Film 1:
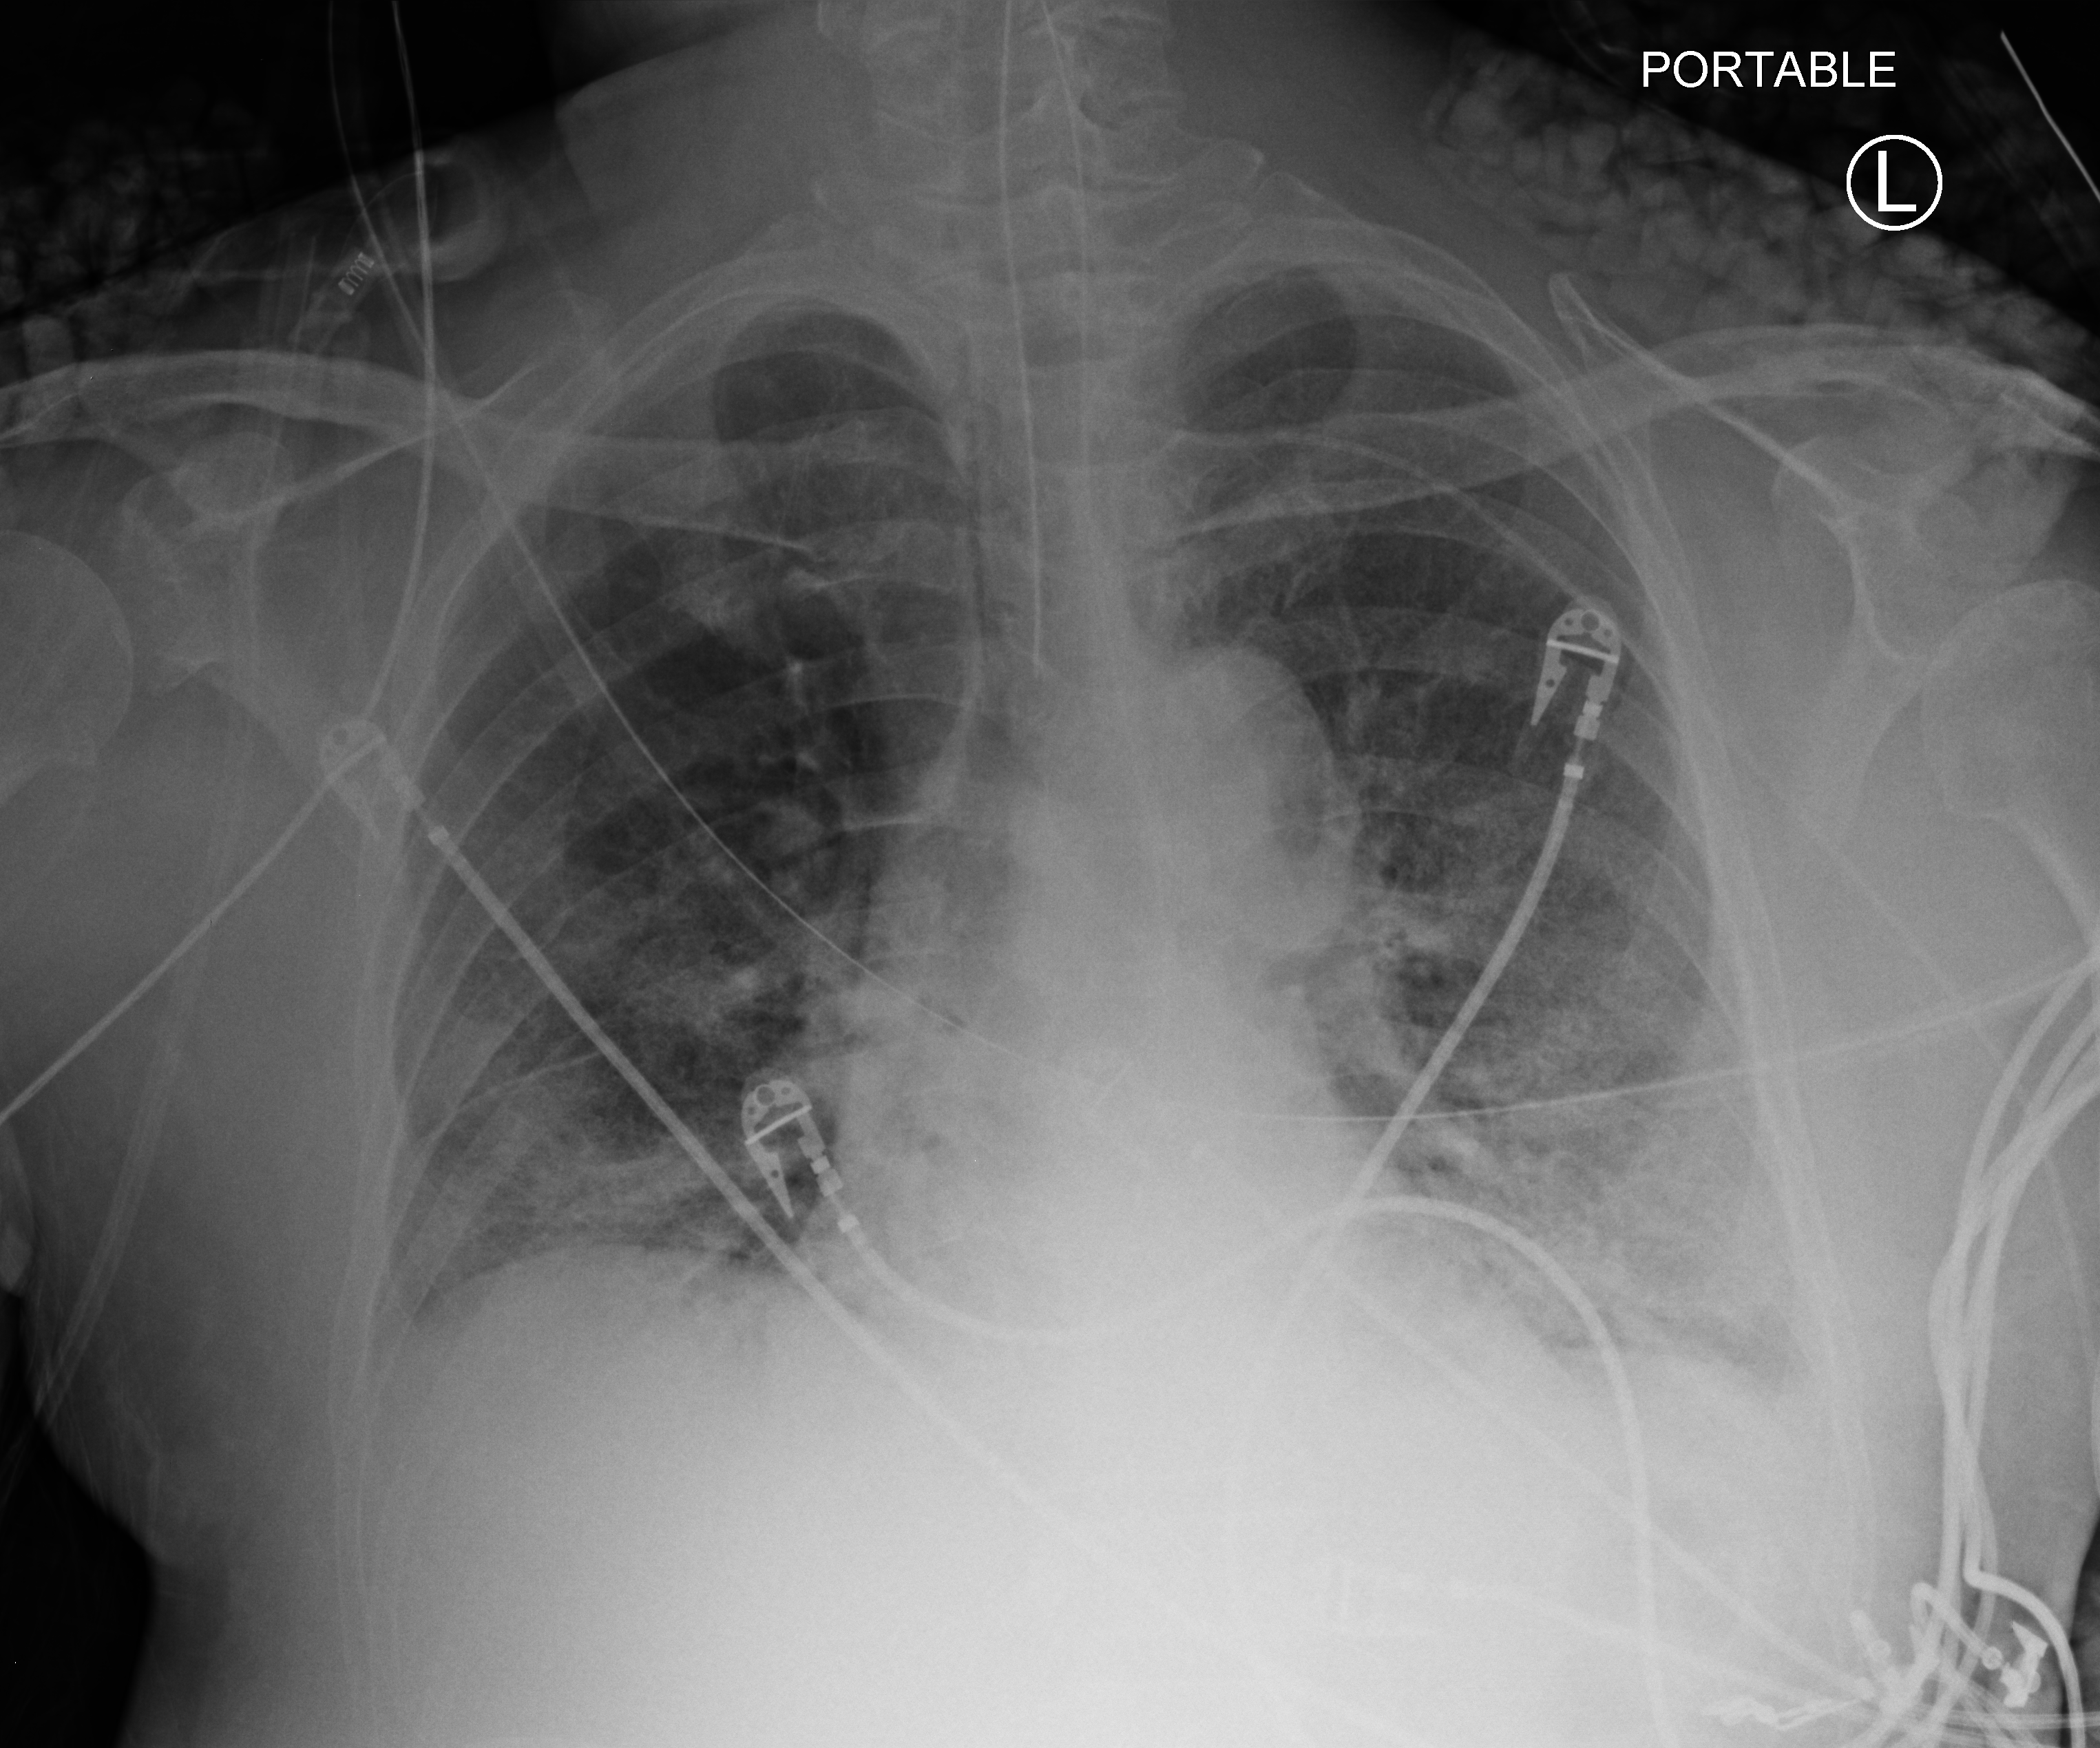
Chest X-ray, frontal view.
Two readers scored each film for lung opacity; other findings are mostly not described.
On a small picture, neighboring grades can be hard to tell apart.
Right lung: ground-glass opacity, involving 25–50%. Left lung: one reader saw ground-glass opacity, involving 51–75%; the other saw mixed opacity, mostly ground-glass, involving 25–50%.
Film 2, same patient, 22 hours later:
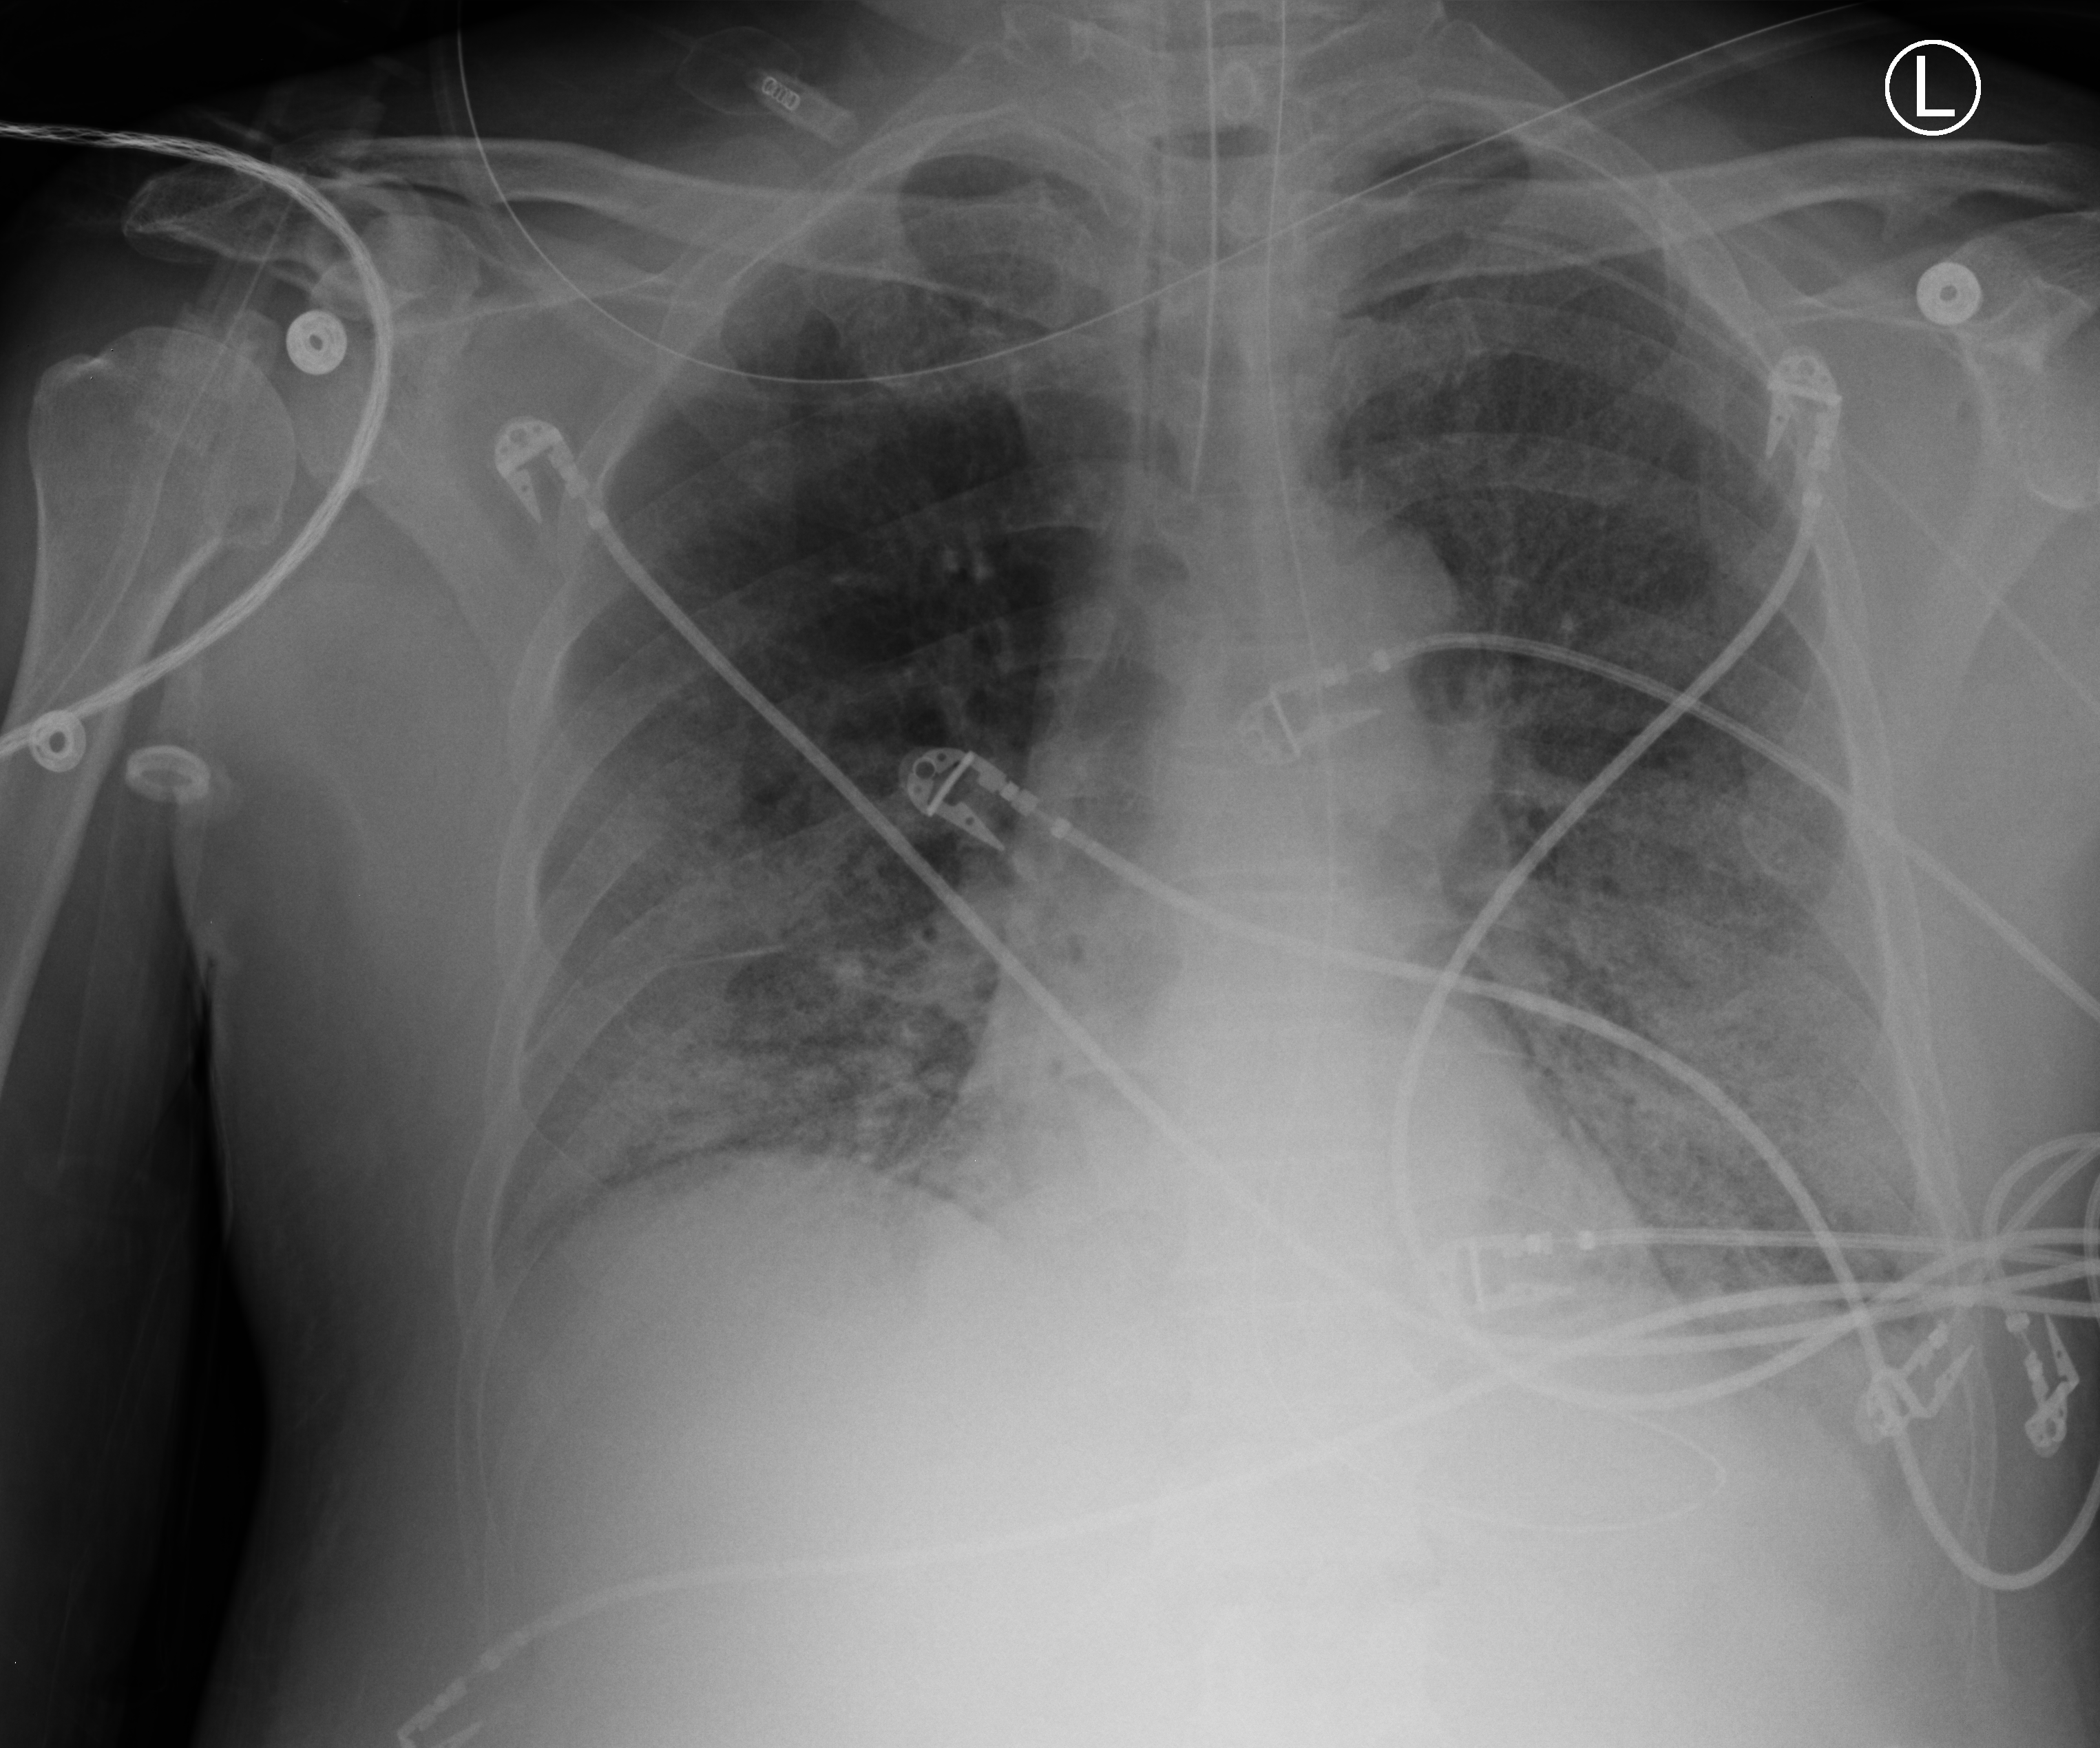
Right lung: one reader saw ground-glass opacity, involving 51–75%; the other saw mixed opacity, mostly ground-glass, involving 25–50%. Left lung: one reader saw ground-glass opacity, involving 51–75%; the other saw mixed opacity, mostly ground-glass, involving 25–50%.
From the first film to the last, mean total extent rose from 4.5 to 5 of 8.